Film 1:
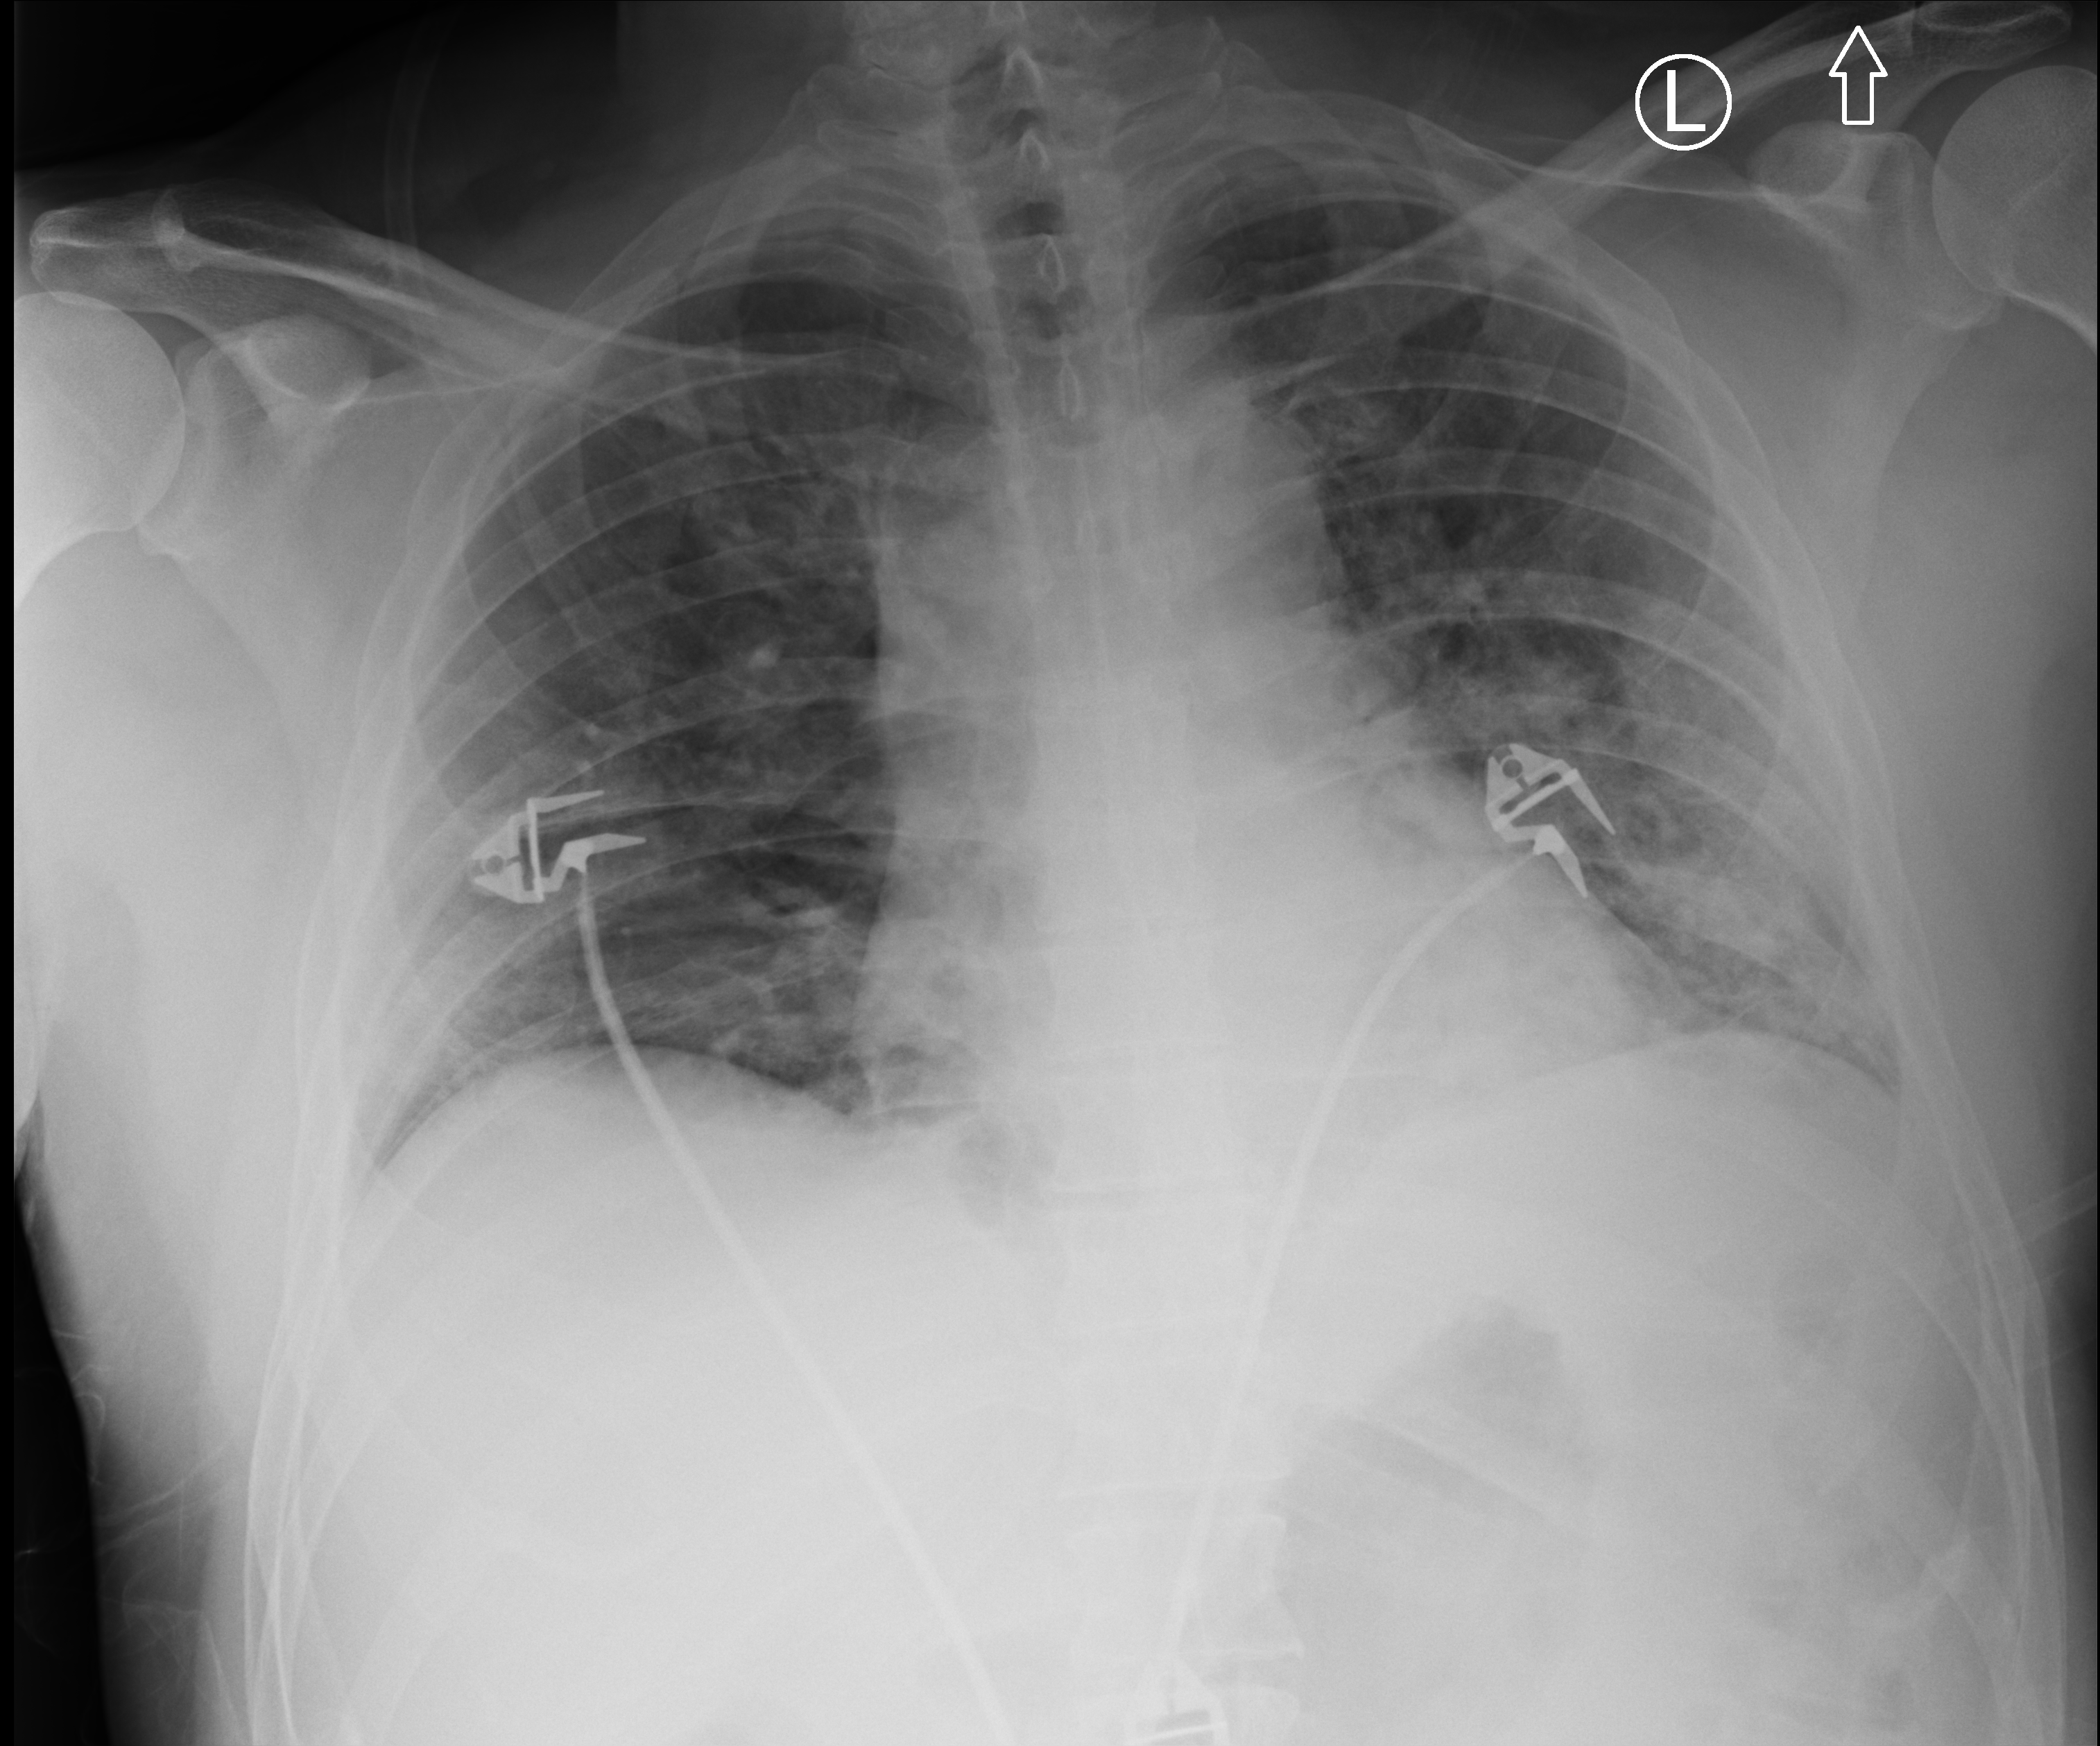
Frontal chest radiograph.
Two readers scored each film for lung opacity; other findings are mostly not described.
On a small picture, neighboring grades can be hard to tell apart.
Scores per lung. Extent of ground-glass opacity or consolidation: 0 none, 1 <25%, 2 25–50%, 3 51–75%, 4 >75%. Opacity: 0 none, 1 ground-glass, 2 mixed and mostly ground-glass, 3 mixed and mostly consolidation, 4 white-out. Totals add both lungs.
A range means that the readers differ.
Right lung extent 0–1, opacity 0–1; left lung extent 2, opacity 2–3. Mean totals: extent 2.5 of 8, opacity 3 of 8.
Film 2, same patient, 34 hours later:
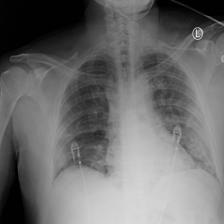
Right lung extent 1, opacity 1; left lung extent 1–2, opacity 2. Mean totals: extent 2.5 of 8, opacity 3 of 8.
Mean total extent is 2.5 of 8 on both the first and the last film.